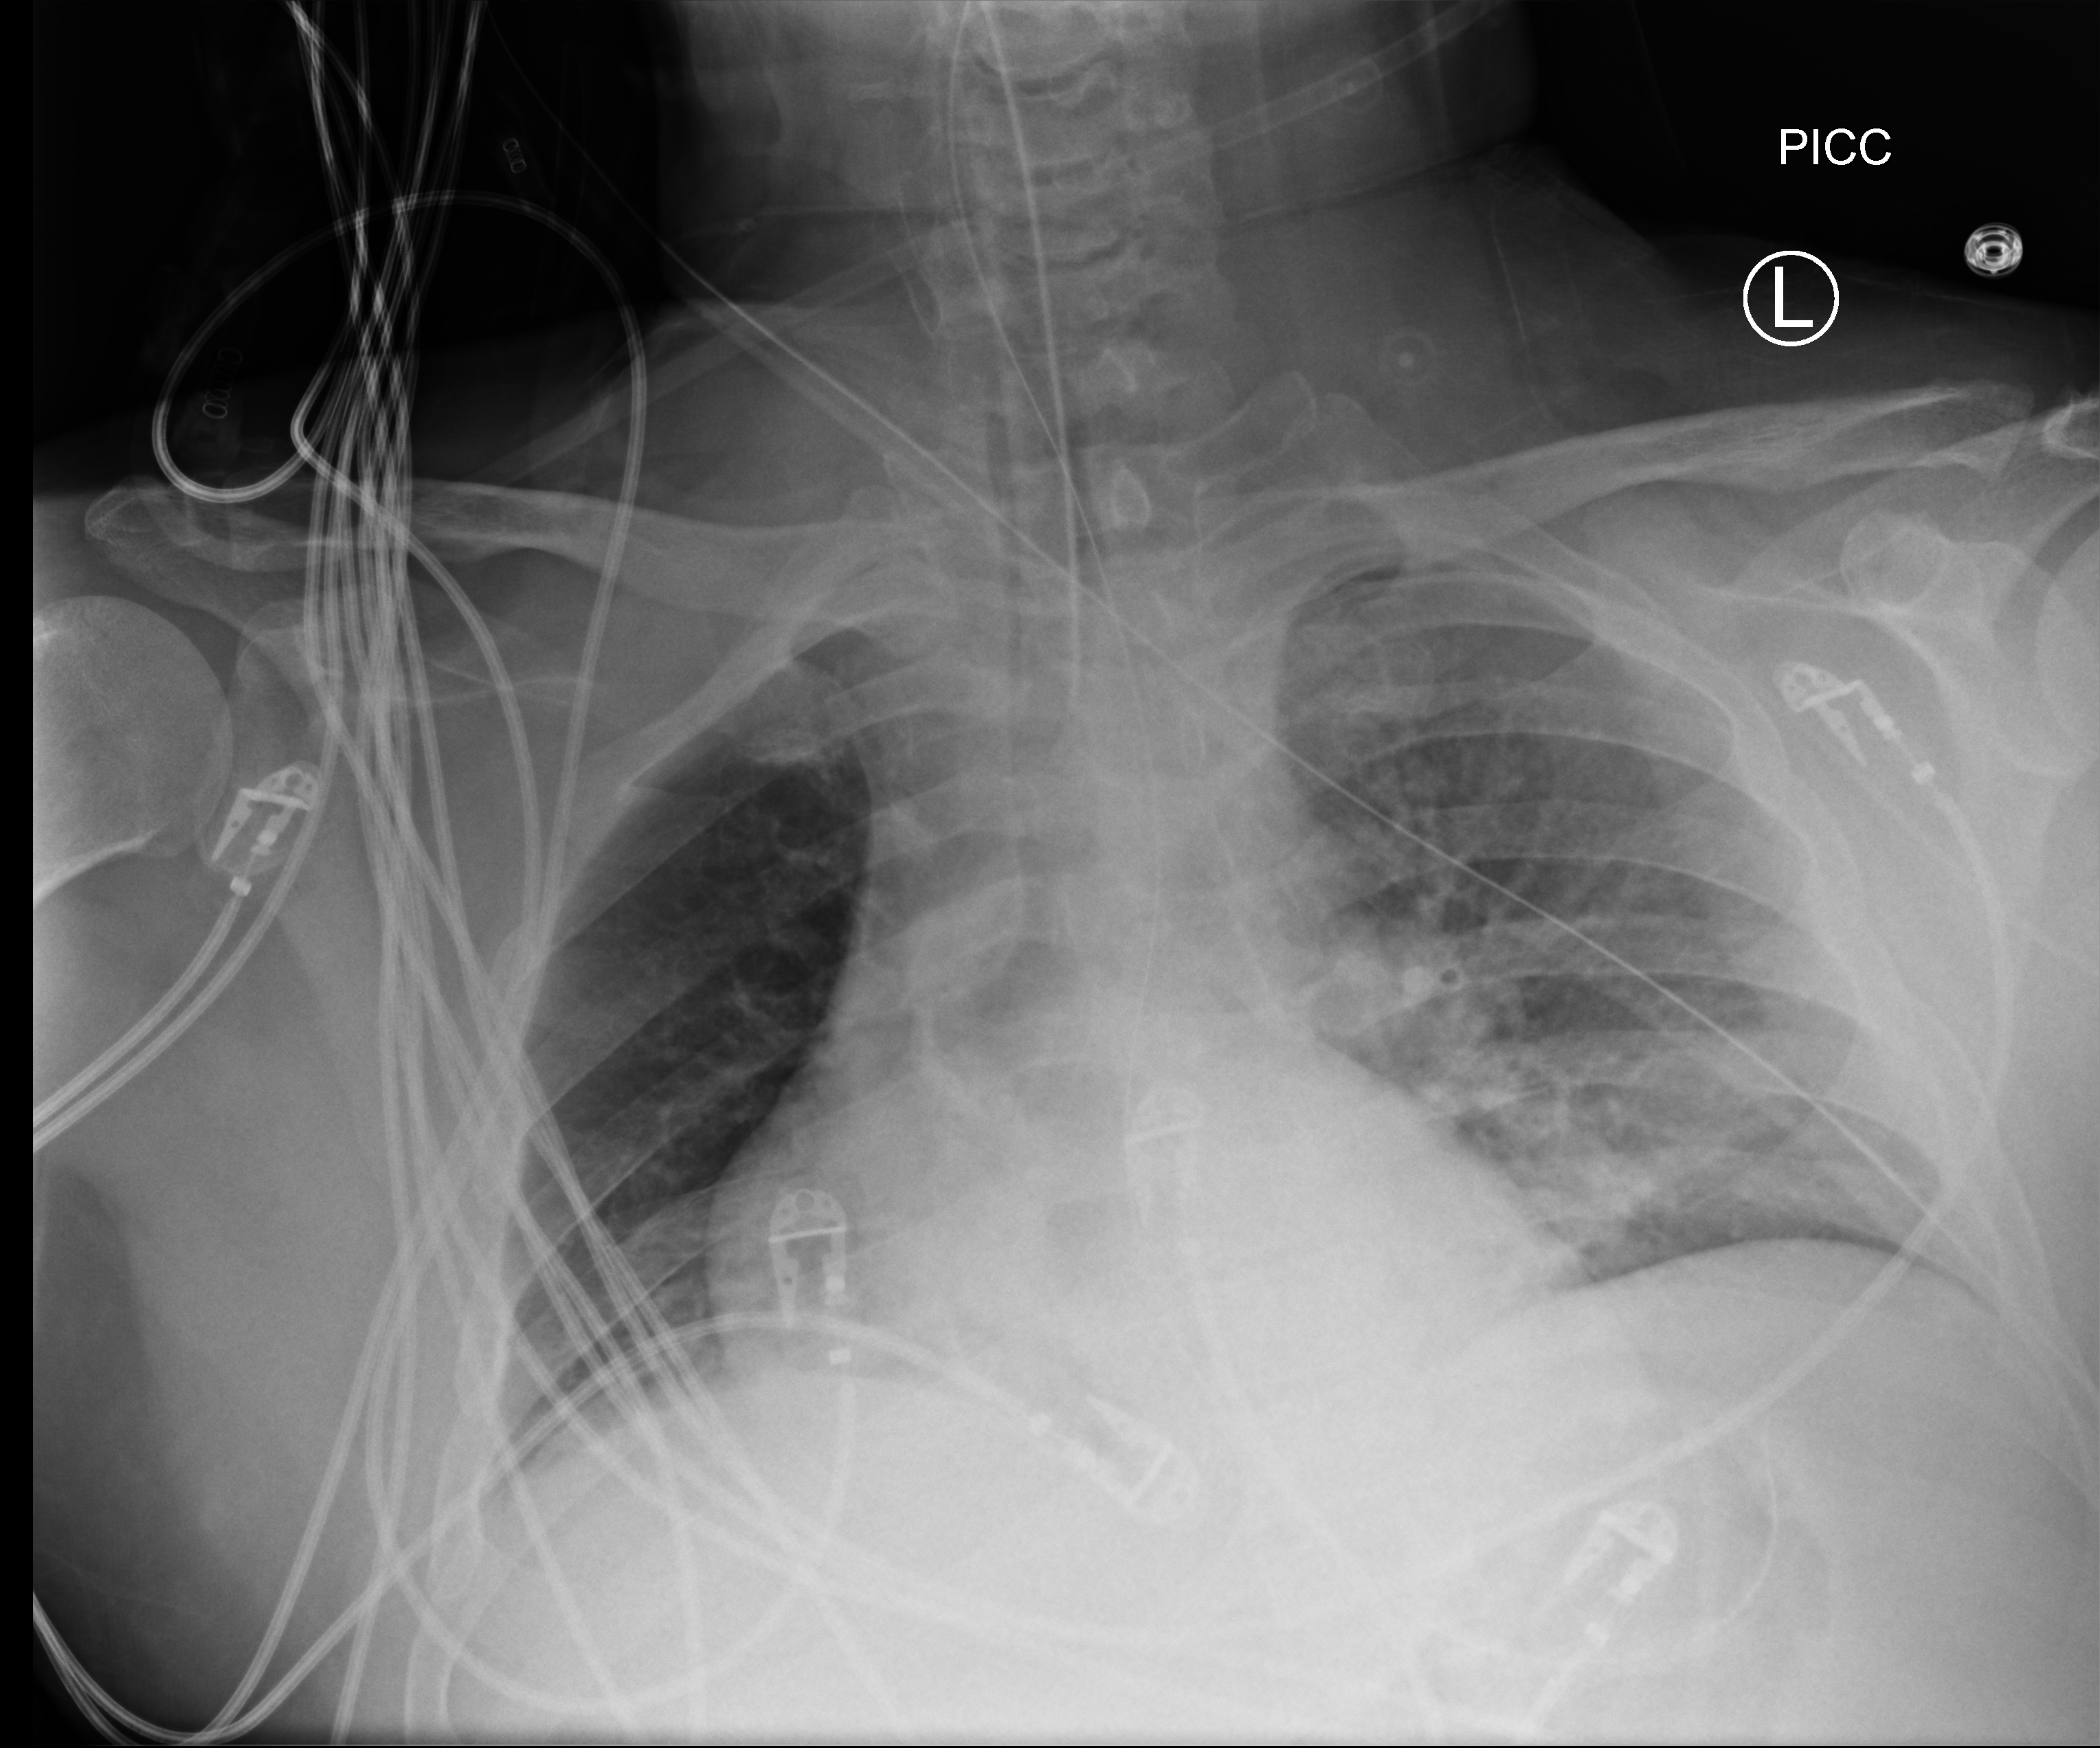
Chest X-ray, frontal view.
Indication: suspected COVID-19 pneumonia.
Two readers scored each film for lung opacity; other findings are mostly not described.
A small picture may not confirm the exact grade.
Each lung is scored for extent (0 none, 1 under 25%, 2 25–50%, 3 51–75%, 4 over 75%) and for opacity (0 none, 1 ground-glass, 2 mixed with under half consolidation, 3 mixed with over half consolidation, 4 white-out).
Reader 1: extent right 0, left 2 (total 2); opacity right 0, left 2 (total 2).
Reader 2: extent right 0, left 3 (total 3); opacity right 0, left 2 (total 2).
Note: rotated film.